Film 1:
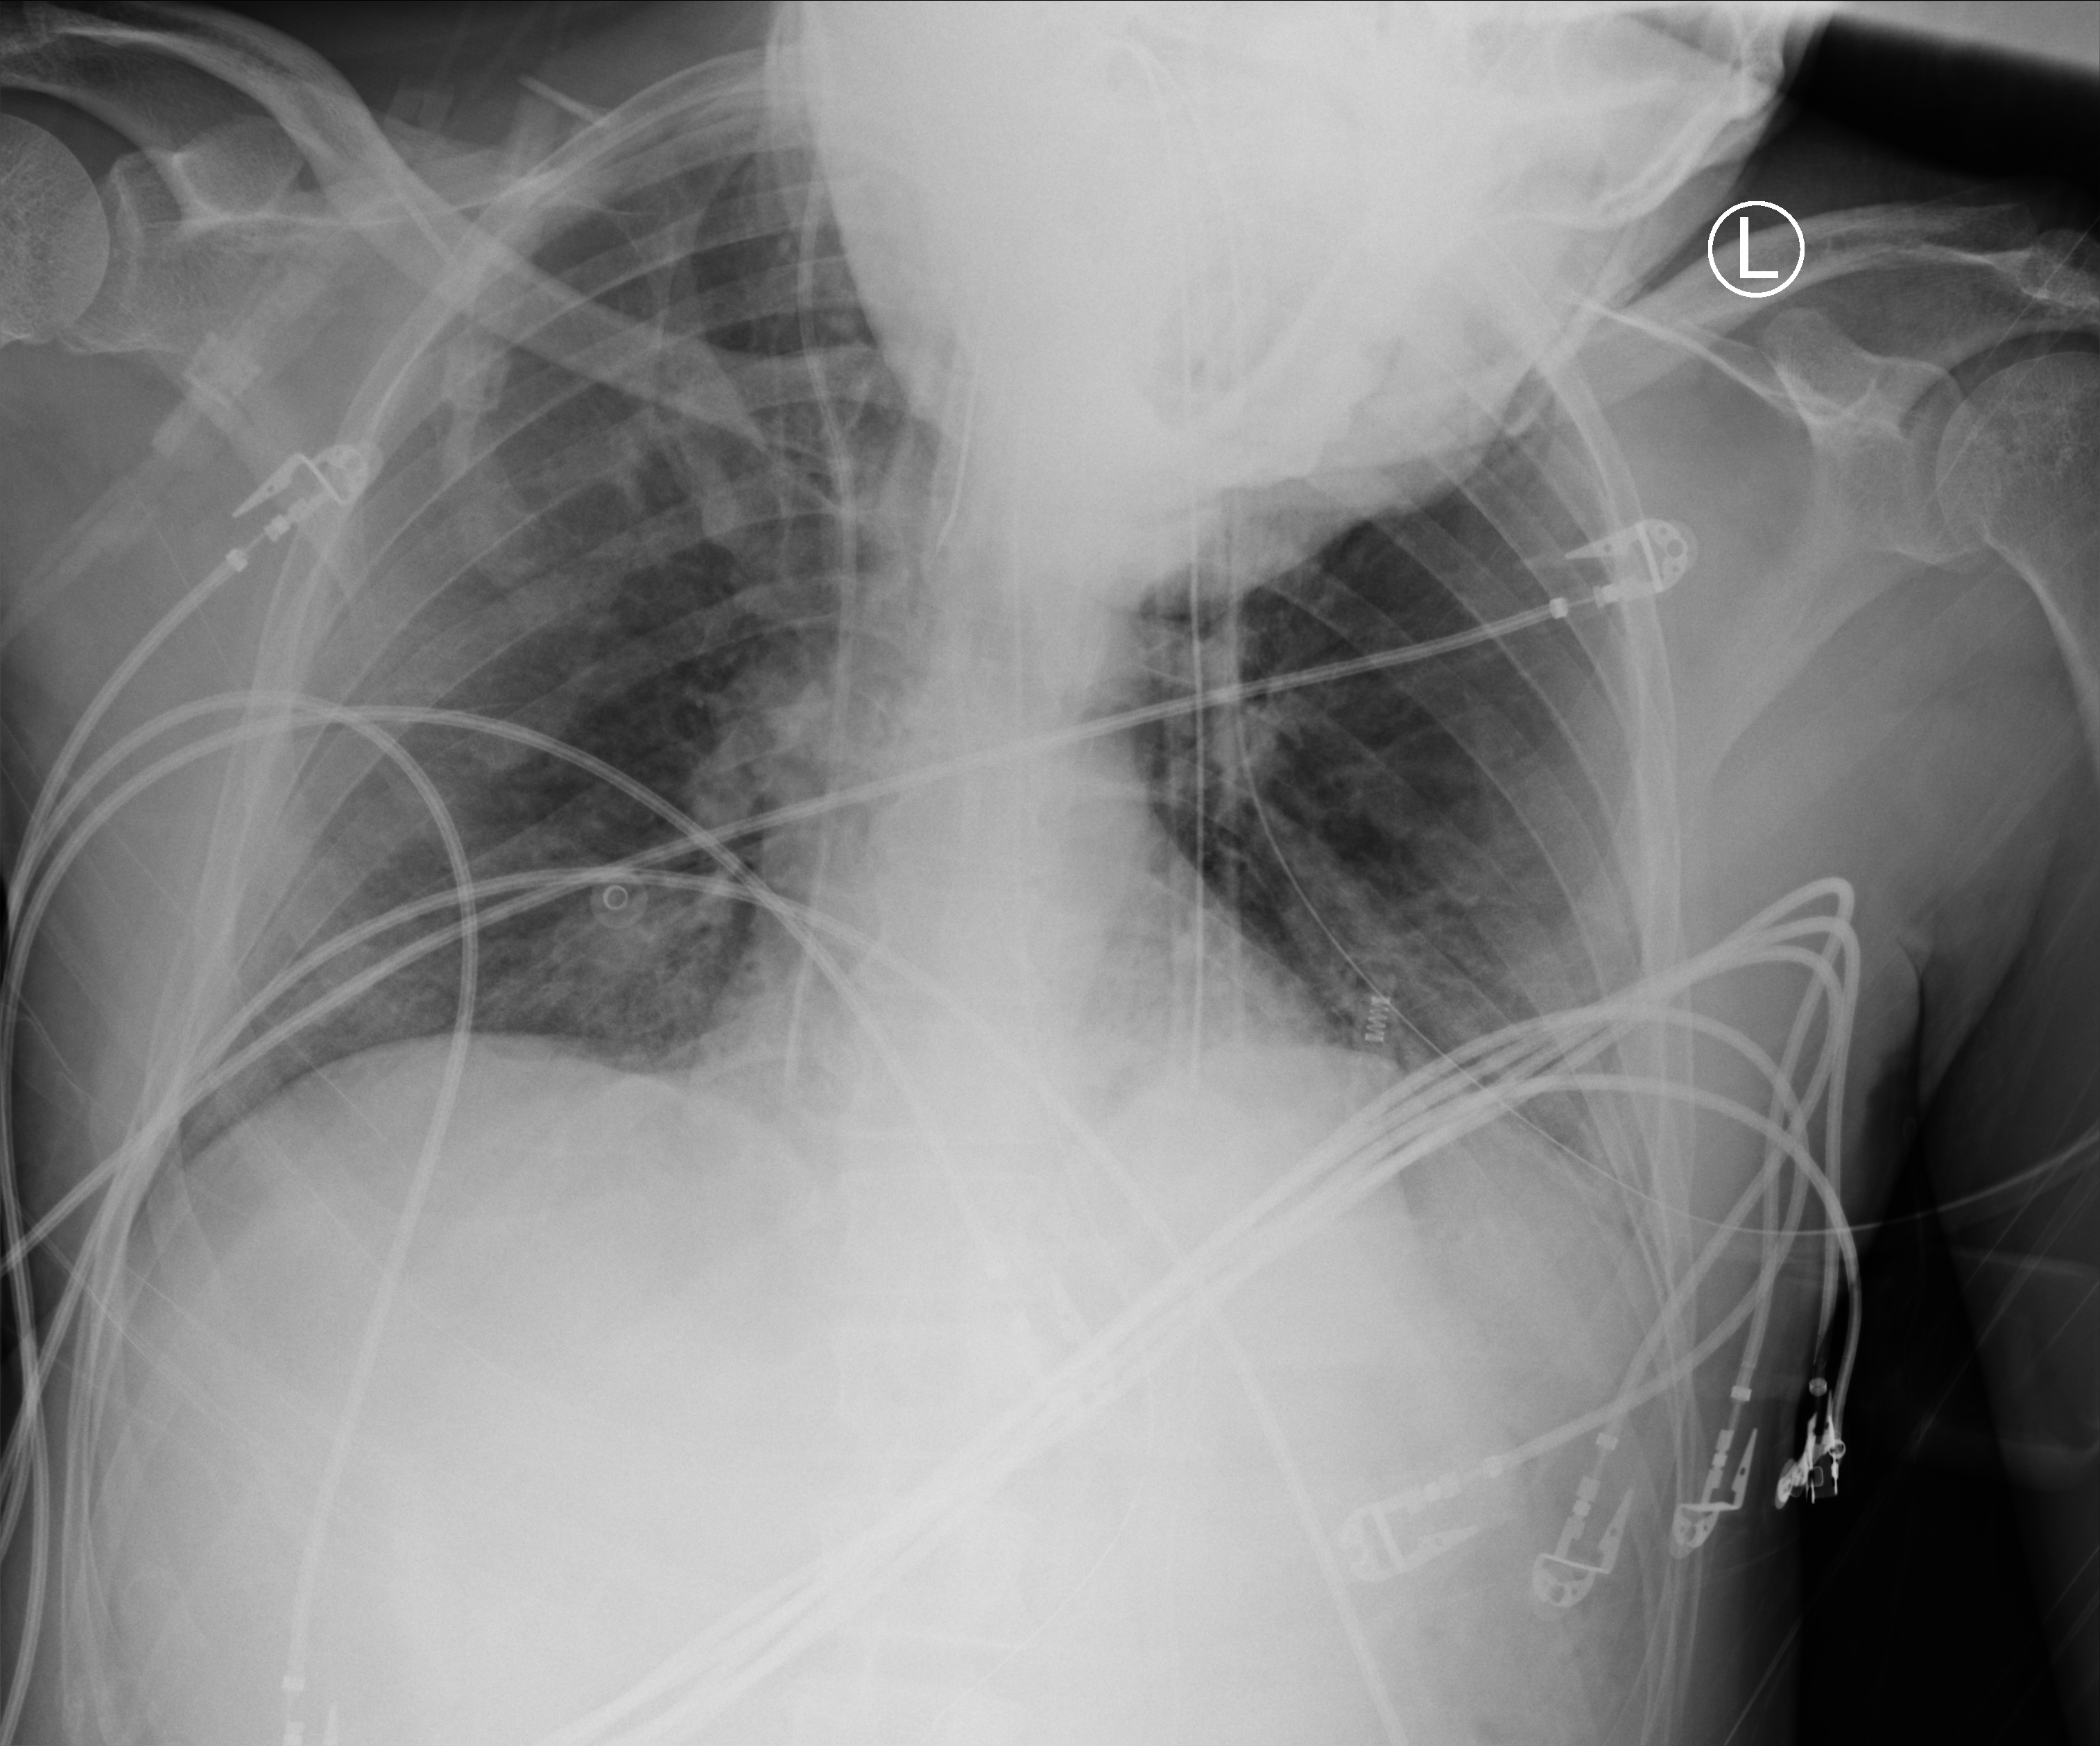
Chest X-ray, frontal view.
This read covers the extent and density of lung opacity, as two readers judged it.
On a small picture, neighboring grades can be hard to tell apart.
Right lung: ground-glass opacity, involving under 25%. Left lung: ground-glass opacity, involving under 25%.
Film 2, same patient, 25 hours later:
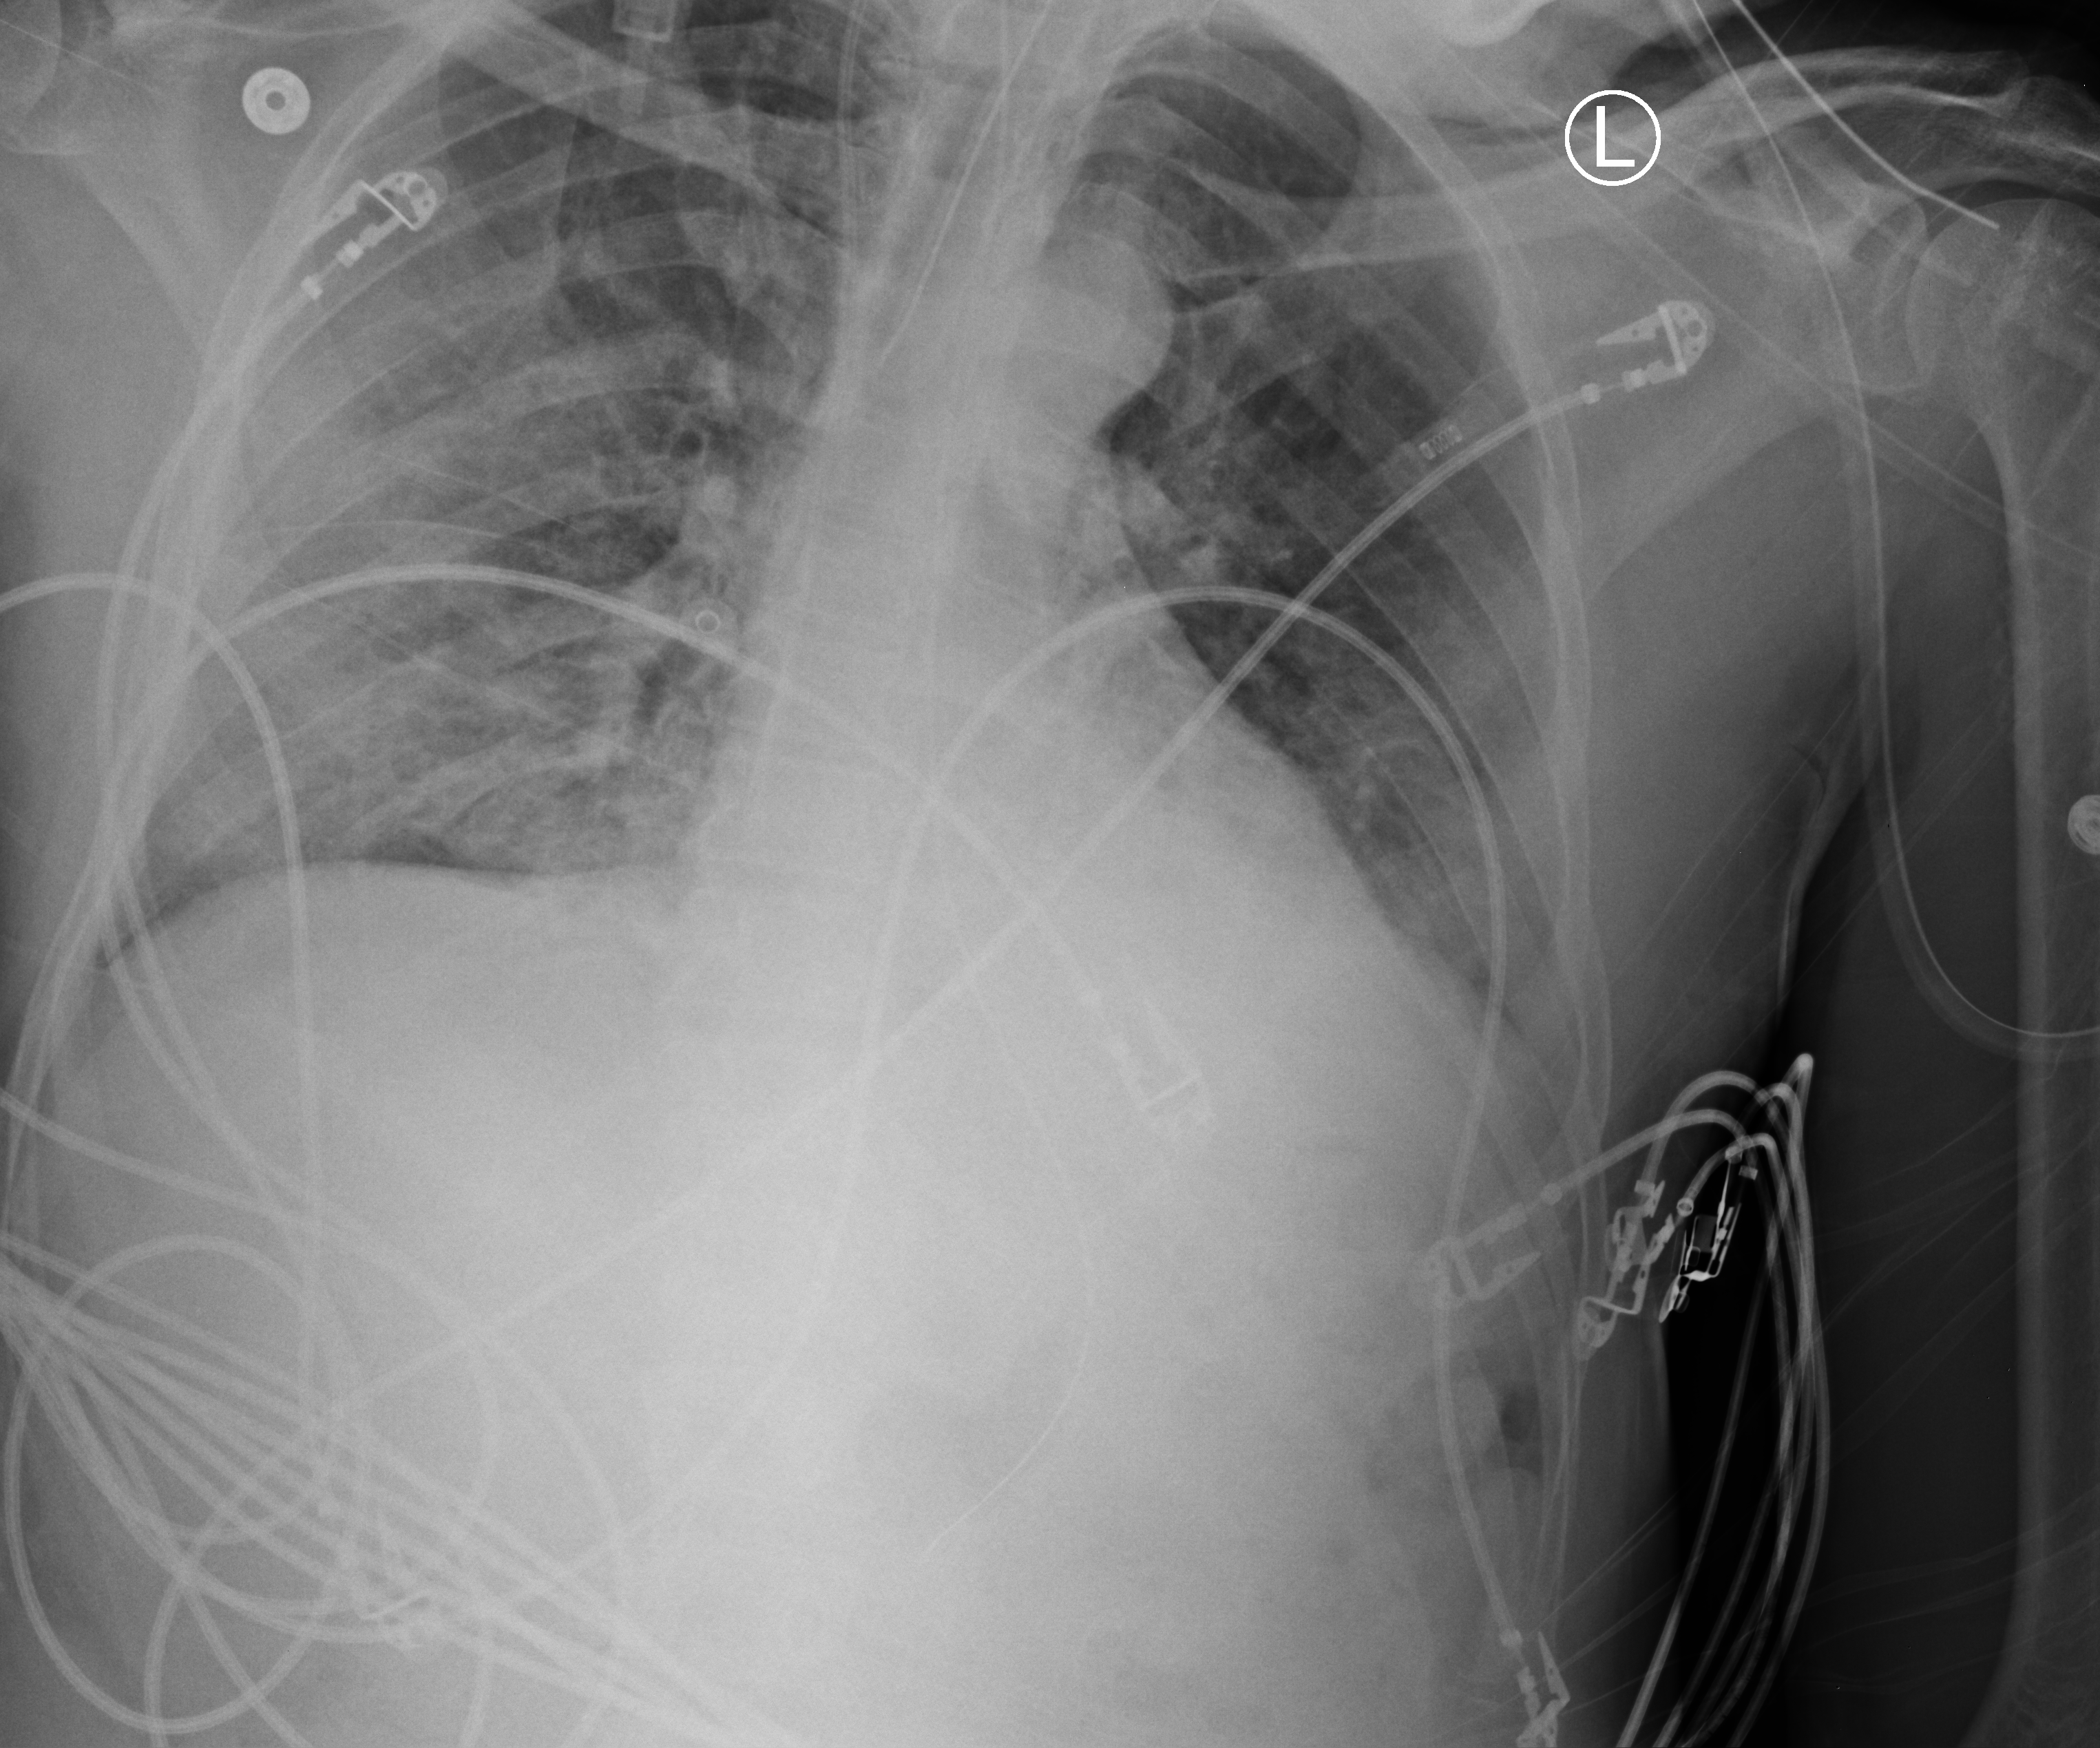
Right lung: one reader saw ground-glass opacity, involving 51–75%; the other saw mixed opacity, mostly ground-glass, involving over 75%. Left lung: ground-glass opacity, involving up to 50% (readers differ).
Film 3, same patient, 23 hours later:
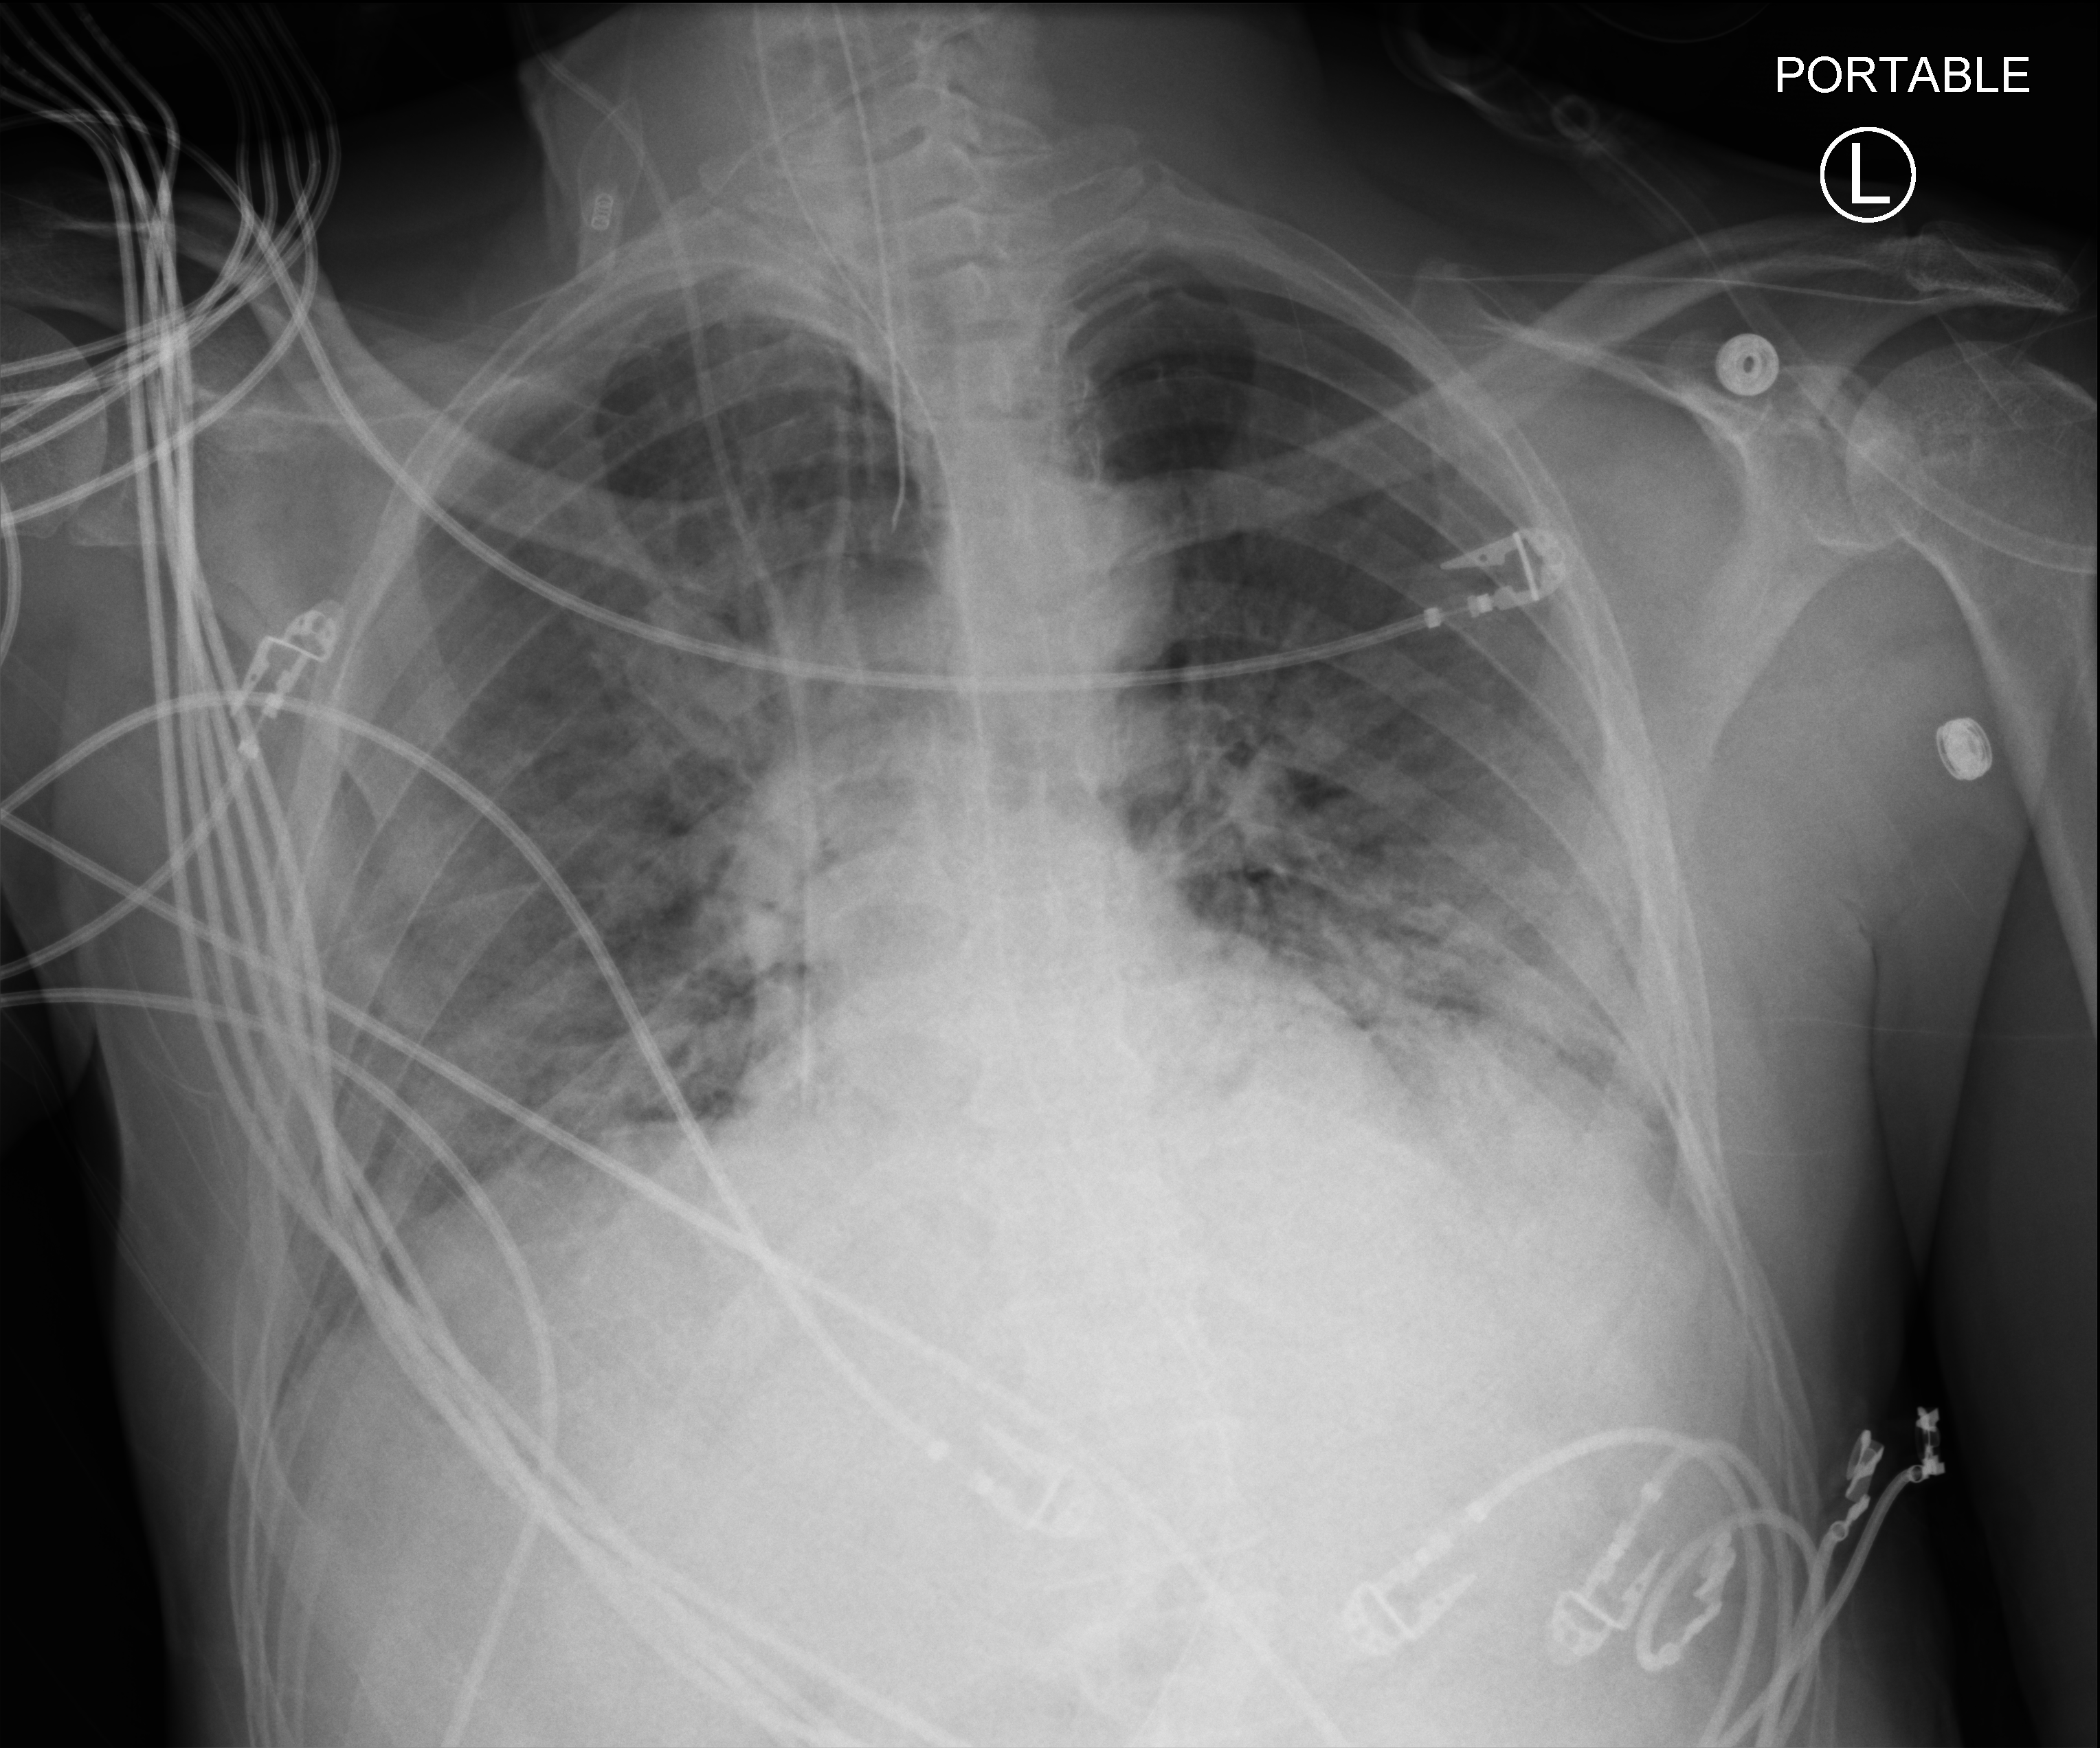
Right lung: ground-glass opacity, involving 51–75%. Left lung: one reader saw ground-glass opacity, involving 25–50%; the other saw mixed opacity, mostly ground-glass, involving under 25%.
Mean total extent rose from 2 of 8 on the first film to 4.5 on the last.